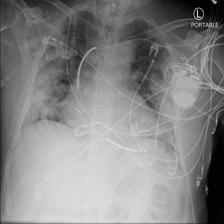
Frontal chest film.
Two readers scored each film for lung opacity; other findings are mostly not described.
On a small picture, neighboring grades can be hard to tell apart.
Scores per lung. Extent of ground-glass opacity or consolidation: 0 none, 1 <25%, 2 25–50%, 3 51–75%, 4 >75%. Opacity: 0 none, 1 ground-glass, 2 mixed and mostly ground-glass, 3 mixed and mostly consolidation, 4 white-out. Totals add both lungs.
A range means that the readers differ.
Right lung extent 3–4, opacity 3; left lung extent 3, opacity 3. Mean totals: extent 6.5 of 8, opacity 6 of 8.